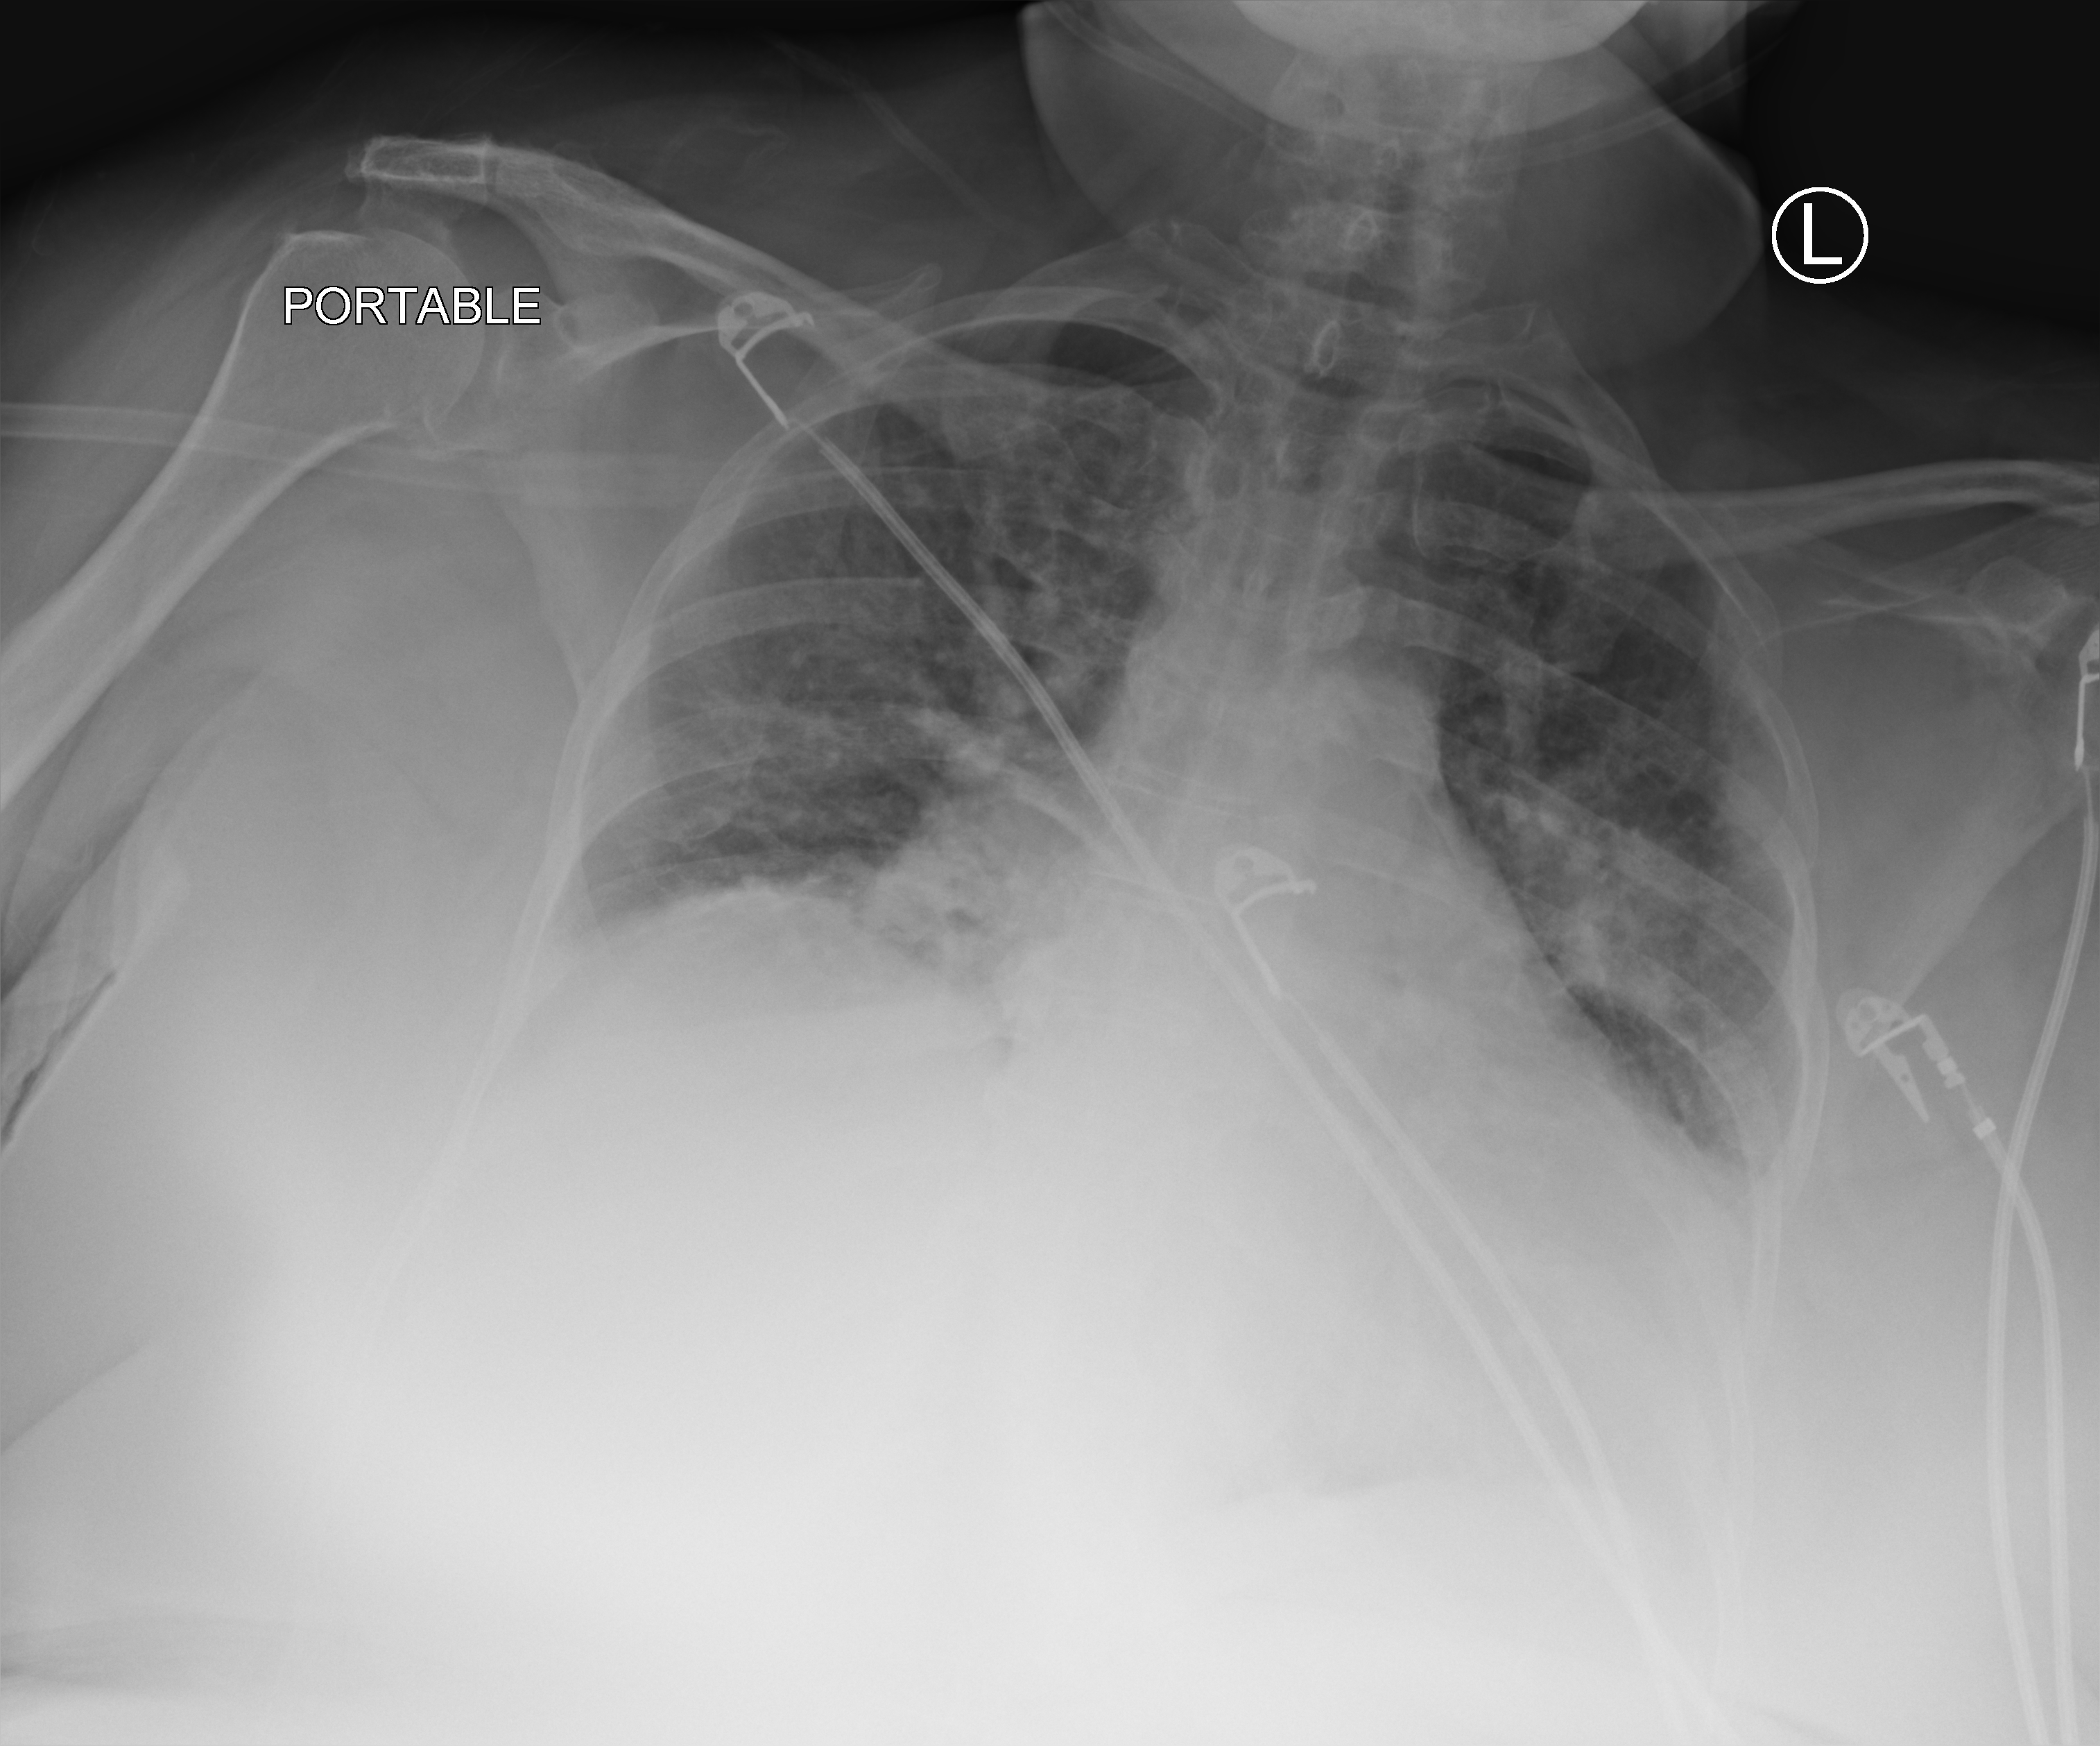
Frontal chest radiograph.
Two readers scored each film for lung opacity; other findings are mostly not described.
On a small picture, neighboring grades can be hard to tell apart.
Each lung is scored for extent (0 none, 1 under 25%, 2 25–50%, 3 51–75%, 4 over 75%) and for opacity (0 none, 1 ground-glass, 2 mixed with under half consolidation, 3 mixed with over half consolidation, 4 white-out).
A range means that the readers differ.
Right lung extent 2–3, opacity 1–2; left lung extent 3, opacity 2. Mean totals: extent 5.5 of 8, opacity 3.5 of 8.